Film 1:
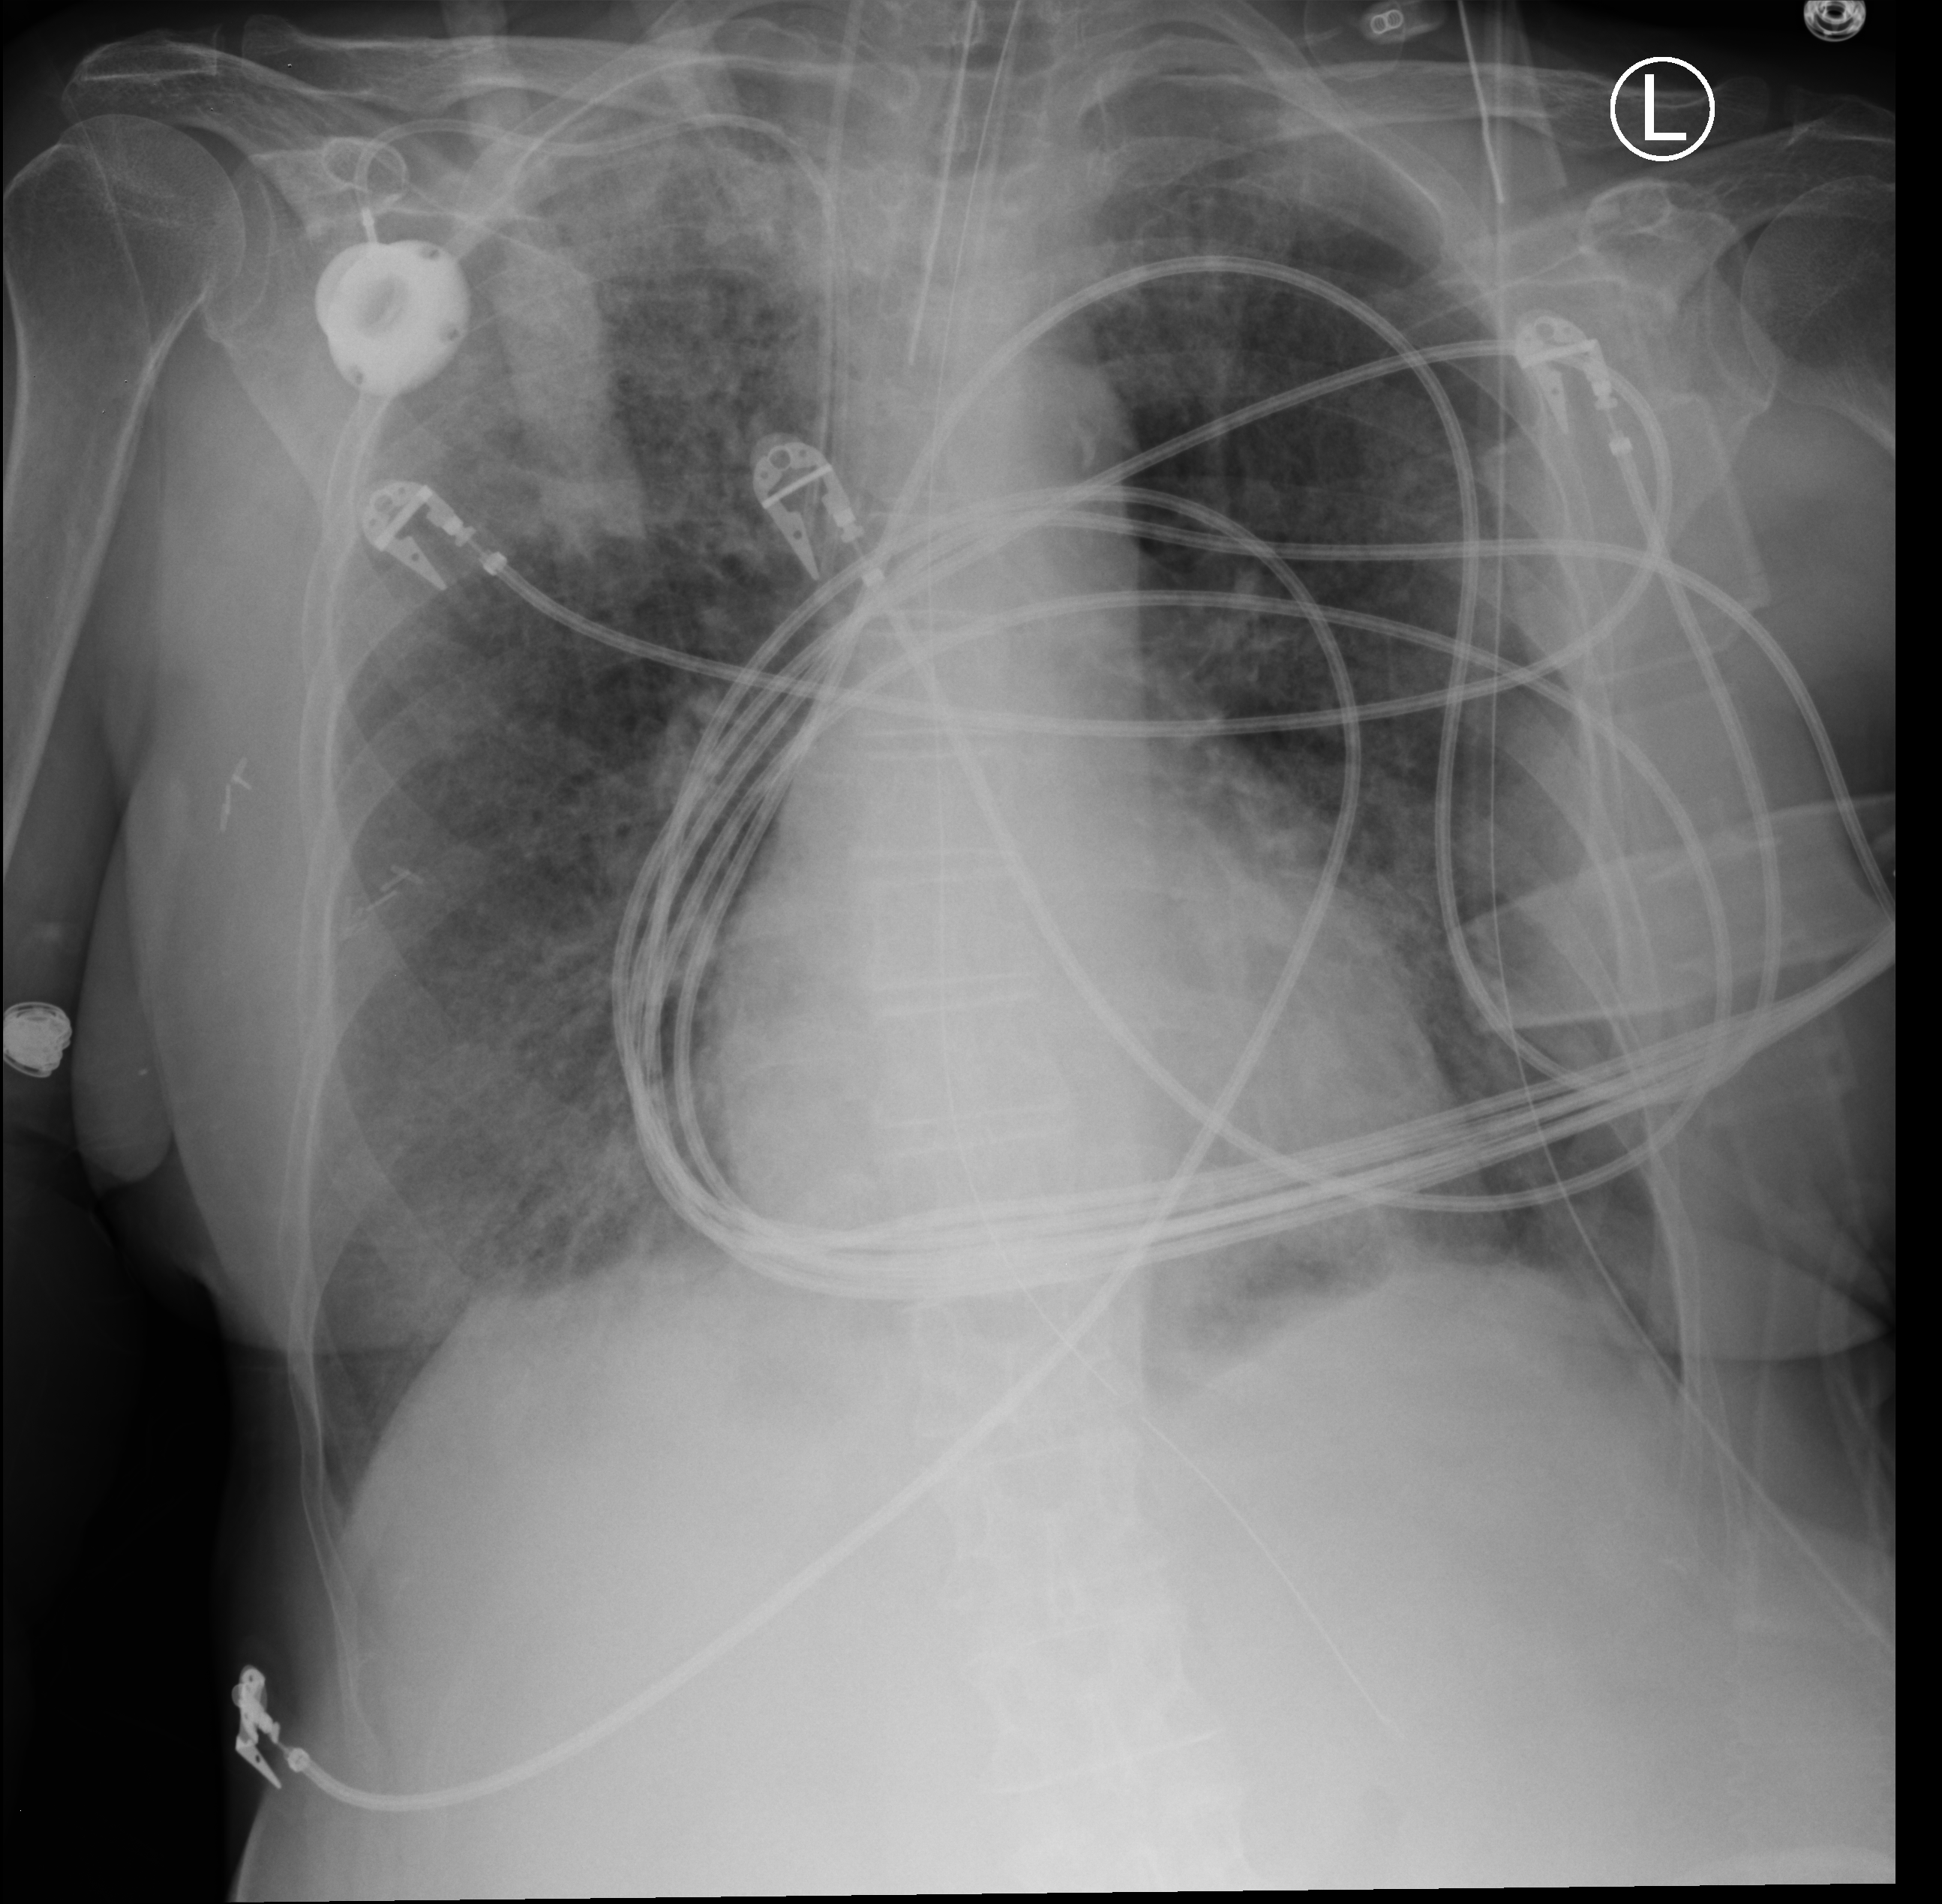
Frontal chest film.
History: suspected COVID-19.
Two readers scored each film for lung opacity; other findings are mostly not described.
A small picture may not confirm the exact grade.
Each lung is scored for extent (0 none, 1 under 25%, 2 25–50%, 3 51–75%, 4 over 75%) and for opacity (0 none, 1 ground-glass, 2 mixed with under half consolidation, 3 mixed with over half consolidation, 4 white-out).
Reader 1: extent right 4, left 2 (total 6); opacity right 2, left 2 (total 4).
Reader 2: extent right 3, left 2 (total 5); opacity right 3, left 1 (total 4).
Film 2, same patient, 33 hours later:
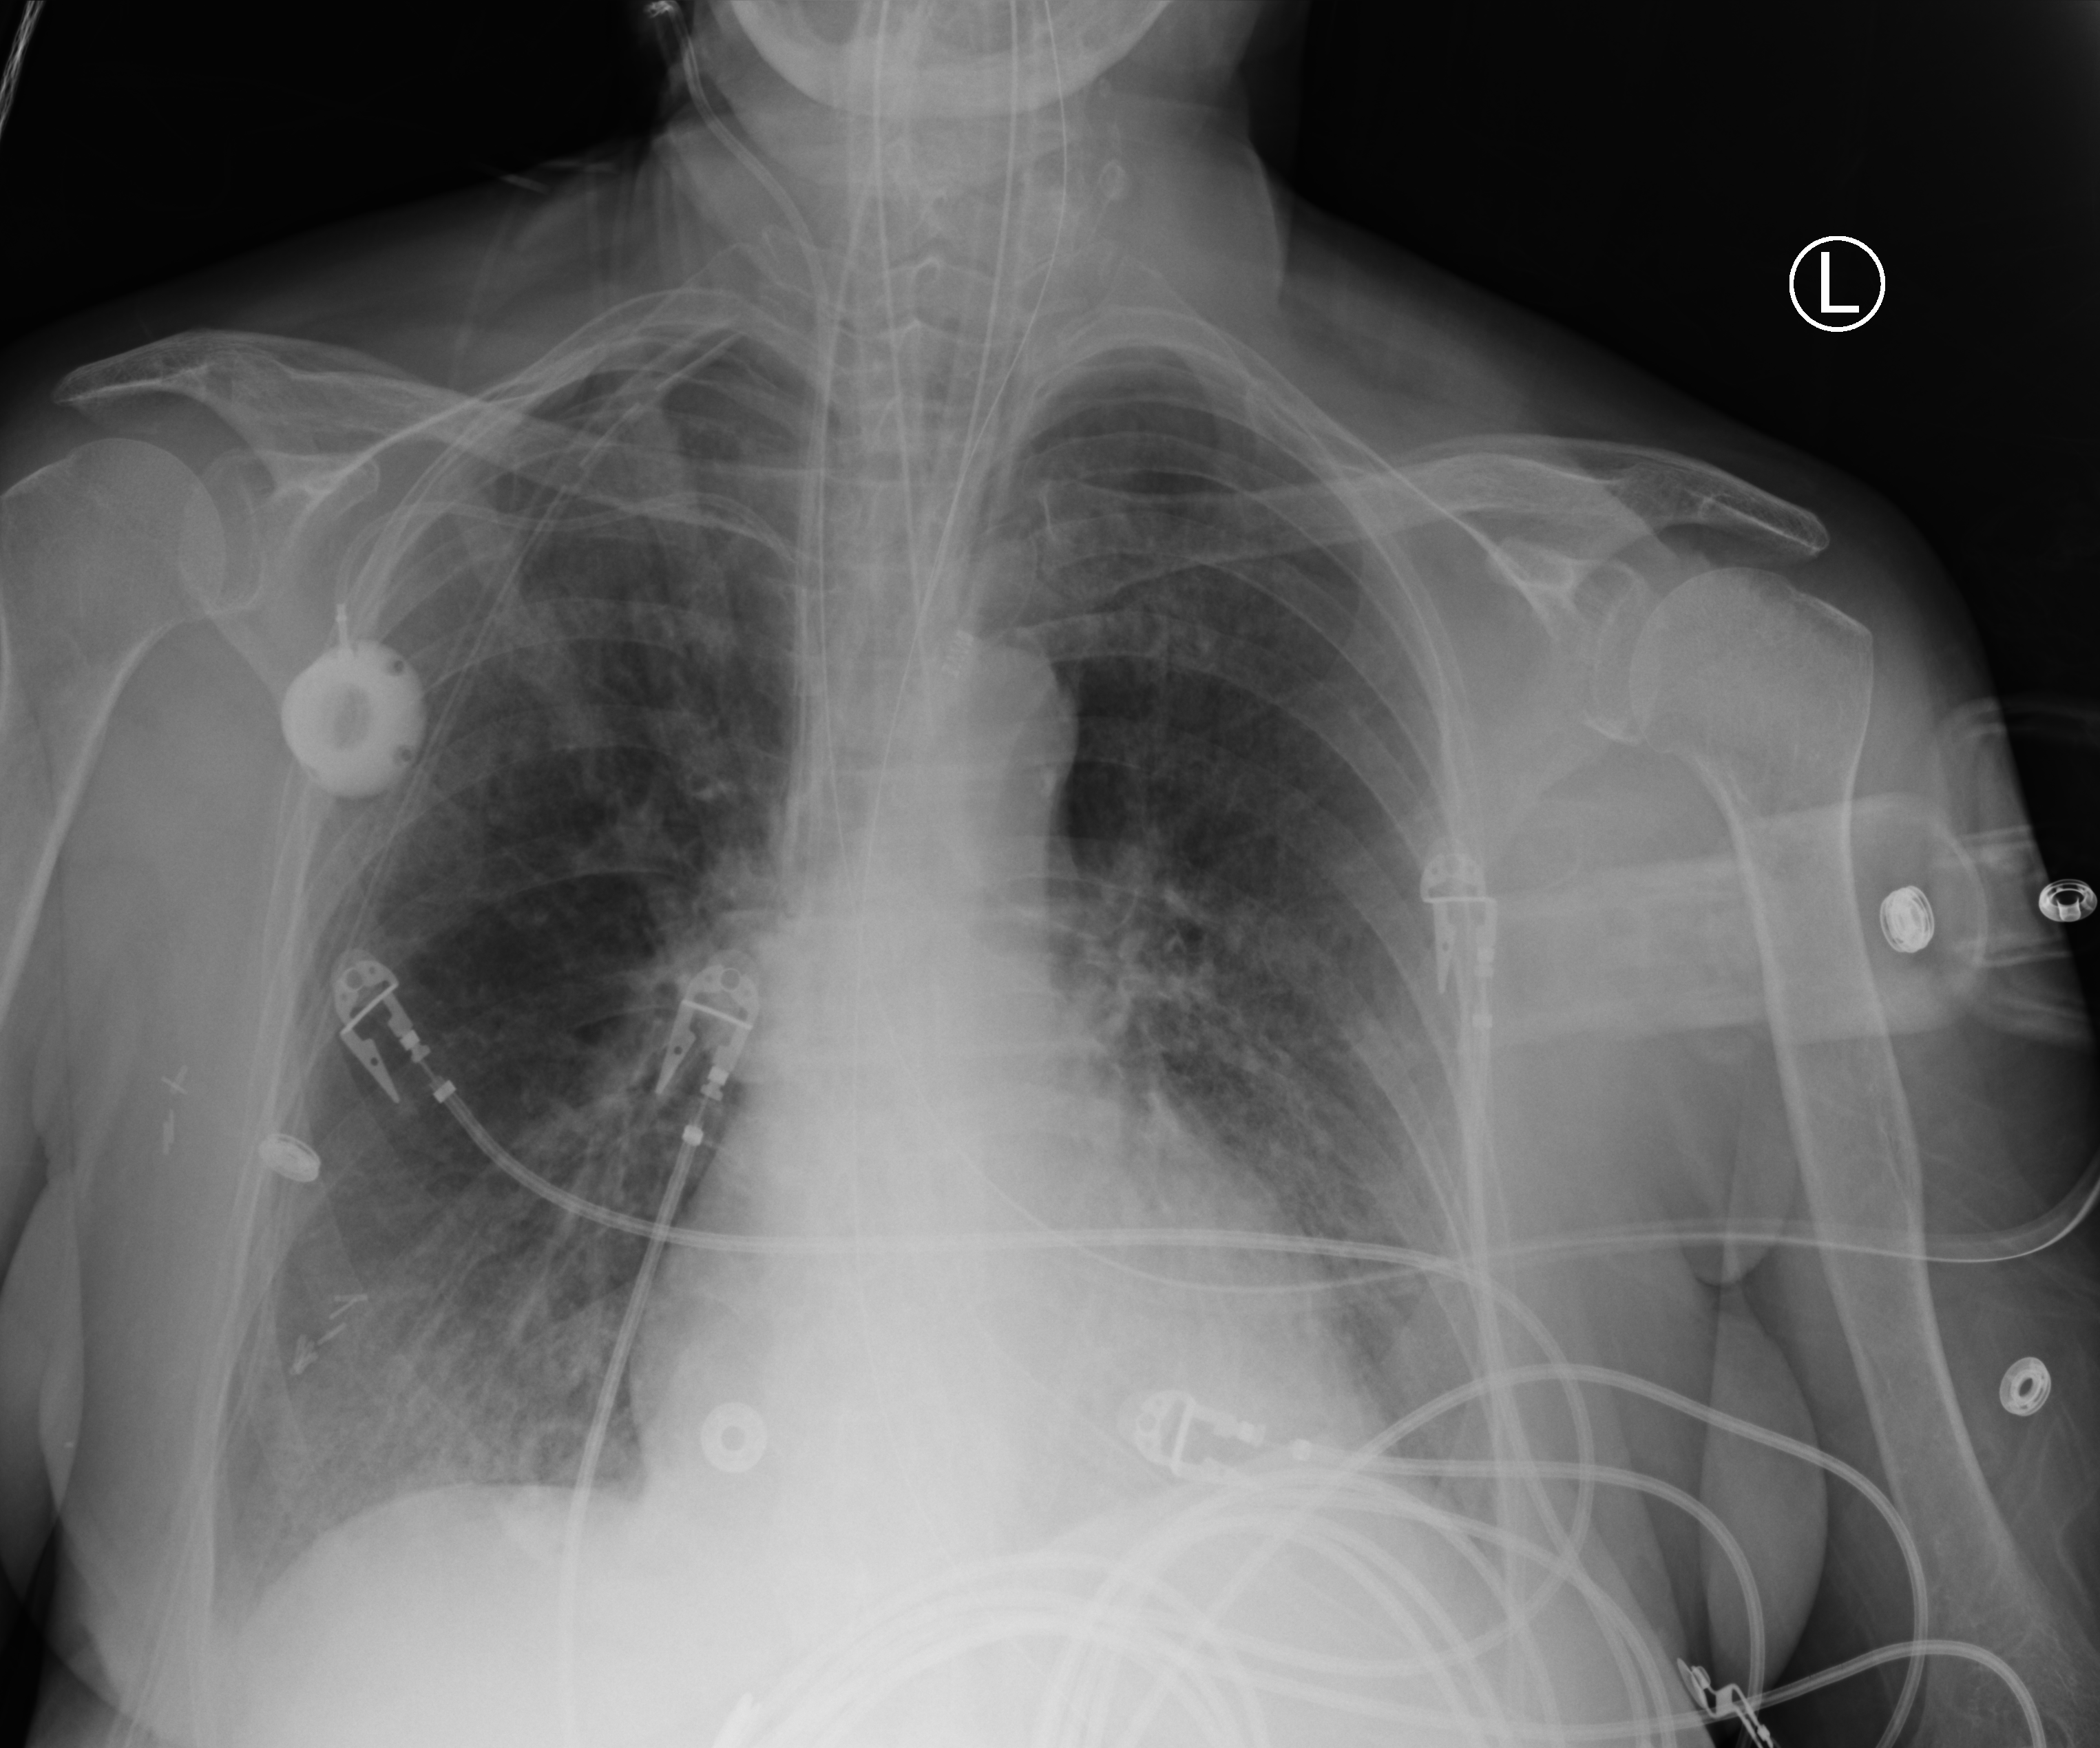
Reader 1: extent right 3, left 1 (total 4); opacity right 2, left 2 (total 4).
Reader 2: extent right 3, left 2 (total 5); opacity right 3, left 1 (total 4).
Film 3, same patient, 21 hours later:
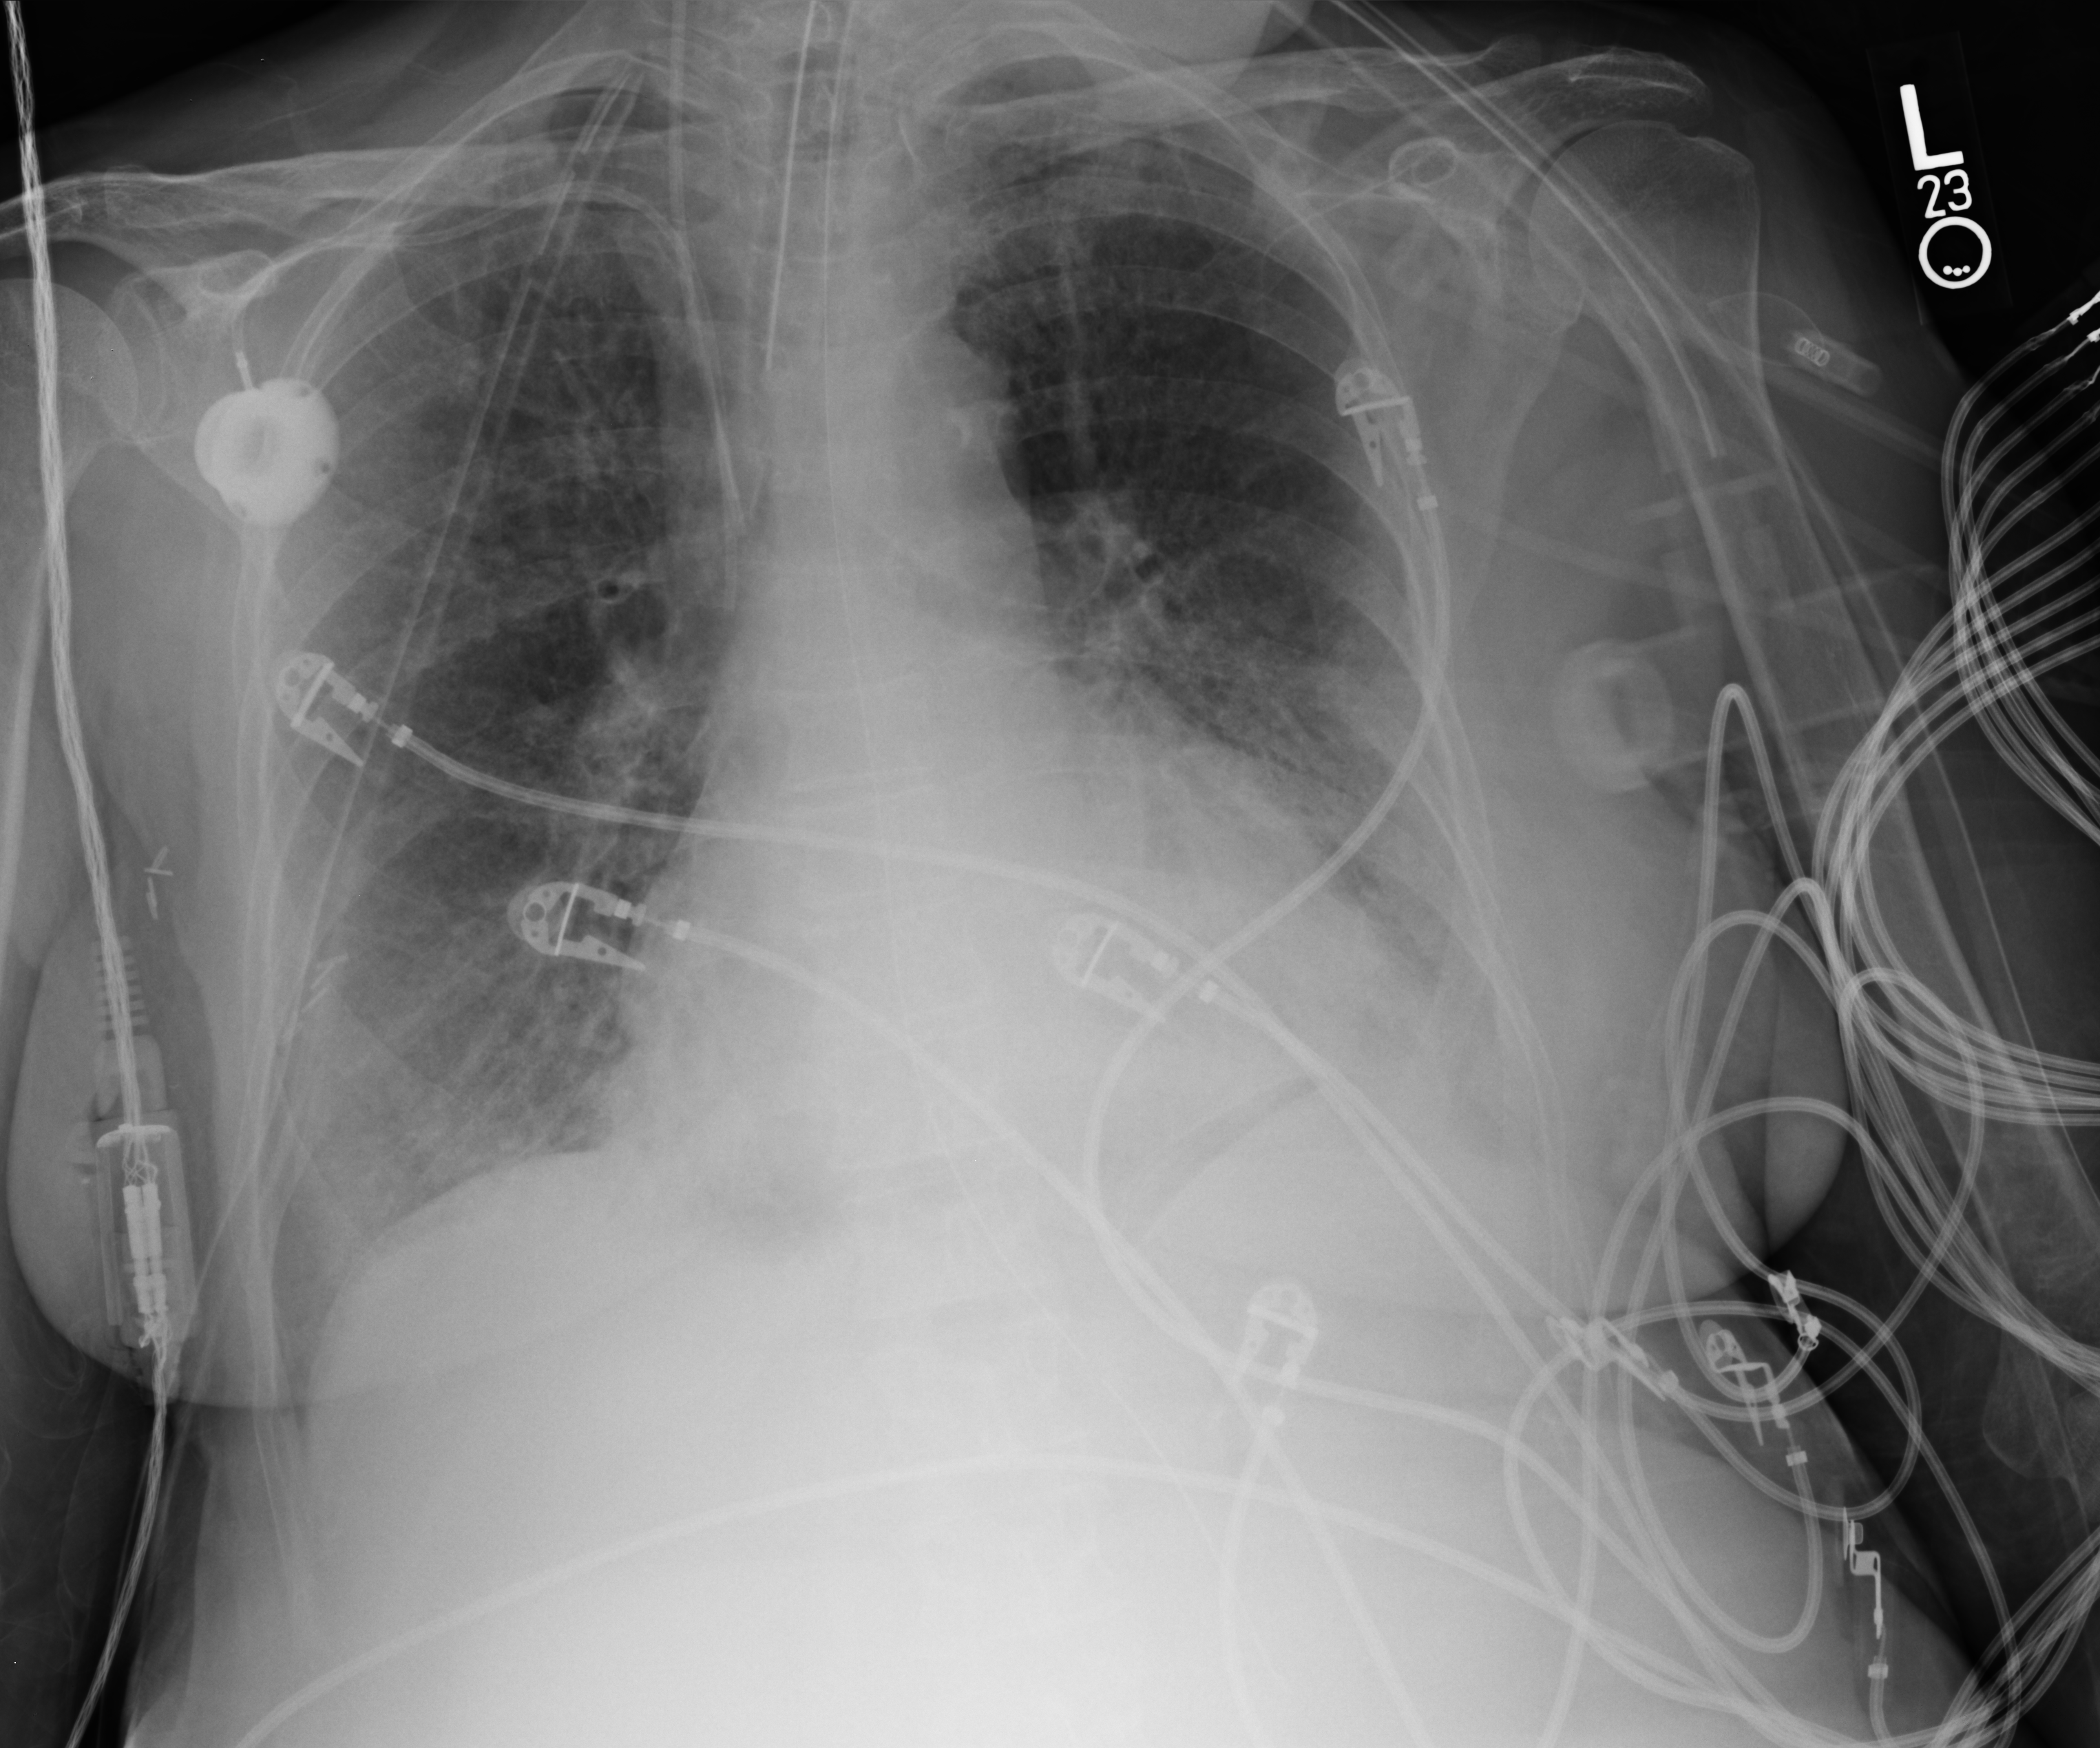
Reader 1: extent right 1, left 2 (total 3); opacity right 2, left 2 (total 4).
Reader 2: extent right 3, left 2 (total 5); opacity right 2, left 1 (total 3).
Mean total extent fell from 5.5 of 8 on the first film to 4 on the last.